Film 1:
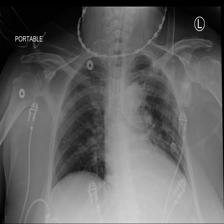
Frontal chest radiograph.
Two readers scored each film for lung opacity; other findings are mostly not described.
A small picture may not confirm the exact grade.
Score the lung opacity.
Right lung: clear. Left lung: clear to one reader; mixed opacity, mostly ground-glass involving under 25% to the other.
Note: small left pleural effusion.
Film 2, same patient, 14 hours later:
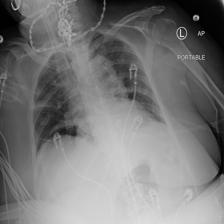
Right lung: clear. Left lung: clear to one reader; mixed opacity, mostly ground-glass involving under 25% to the other.
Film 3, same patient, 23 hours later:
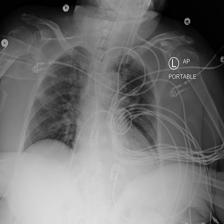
Right lung: clear. Left lung: clear to one reader; mixed opacity, mostly ground-glass involving under 25% to the other.
The first and last films have the same mean total extent, 0.5 of 8.